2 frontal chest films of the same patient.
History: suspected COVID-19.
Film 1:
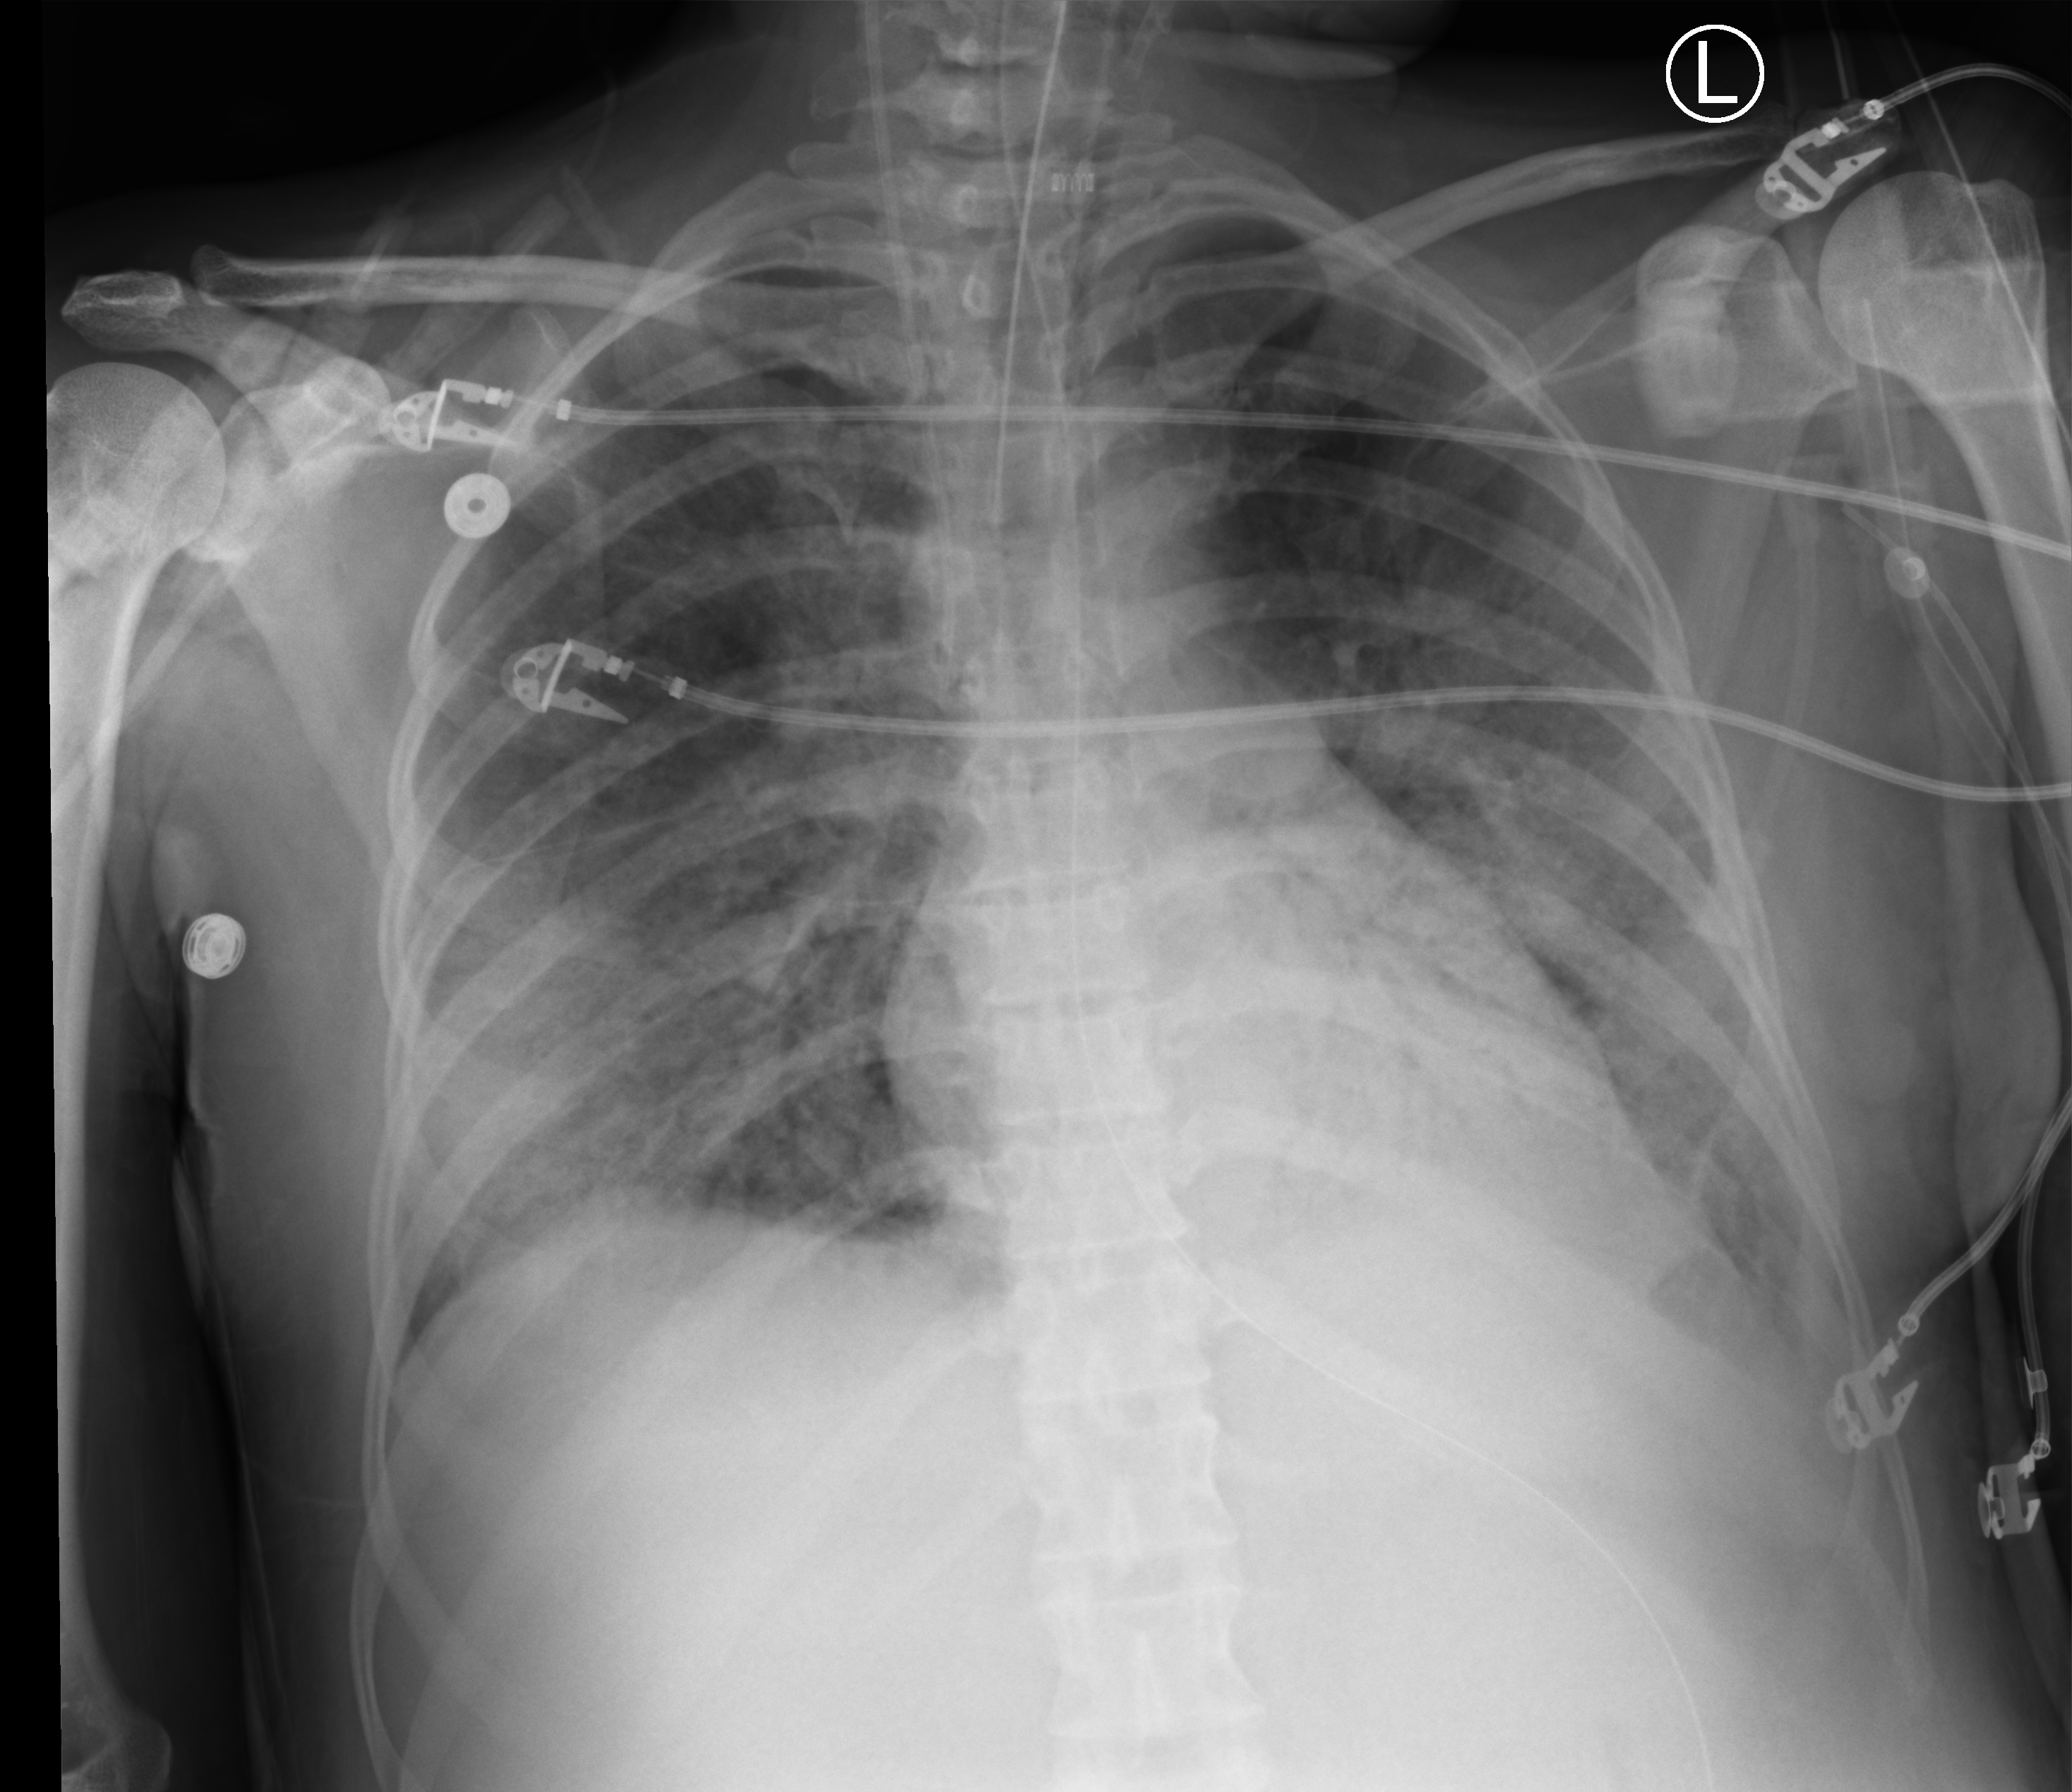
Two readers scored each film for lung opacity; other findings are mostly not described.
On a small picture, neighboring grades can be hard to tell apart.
Right lung: mixed opacity, mostly ground-glass, involving 51–75%. Left lung: mixed opacity, mostly ground-glass, involving 51–75%.
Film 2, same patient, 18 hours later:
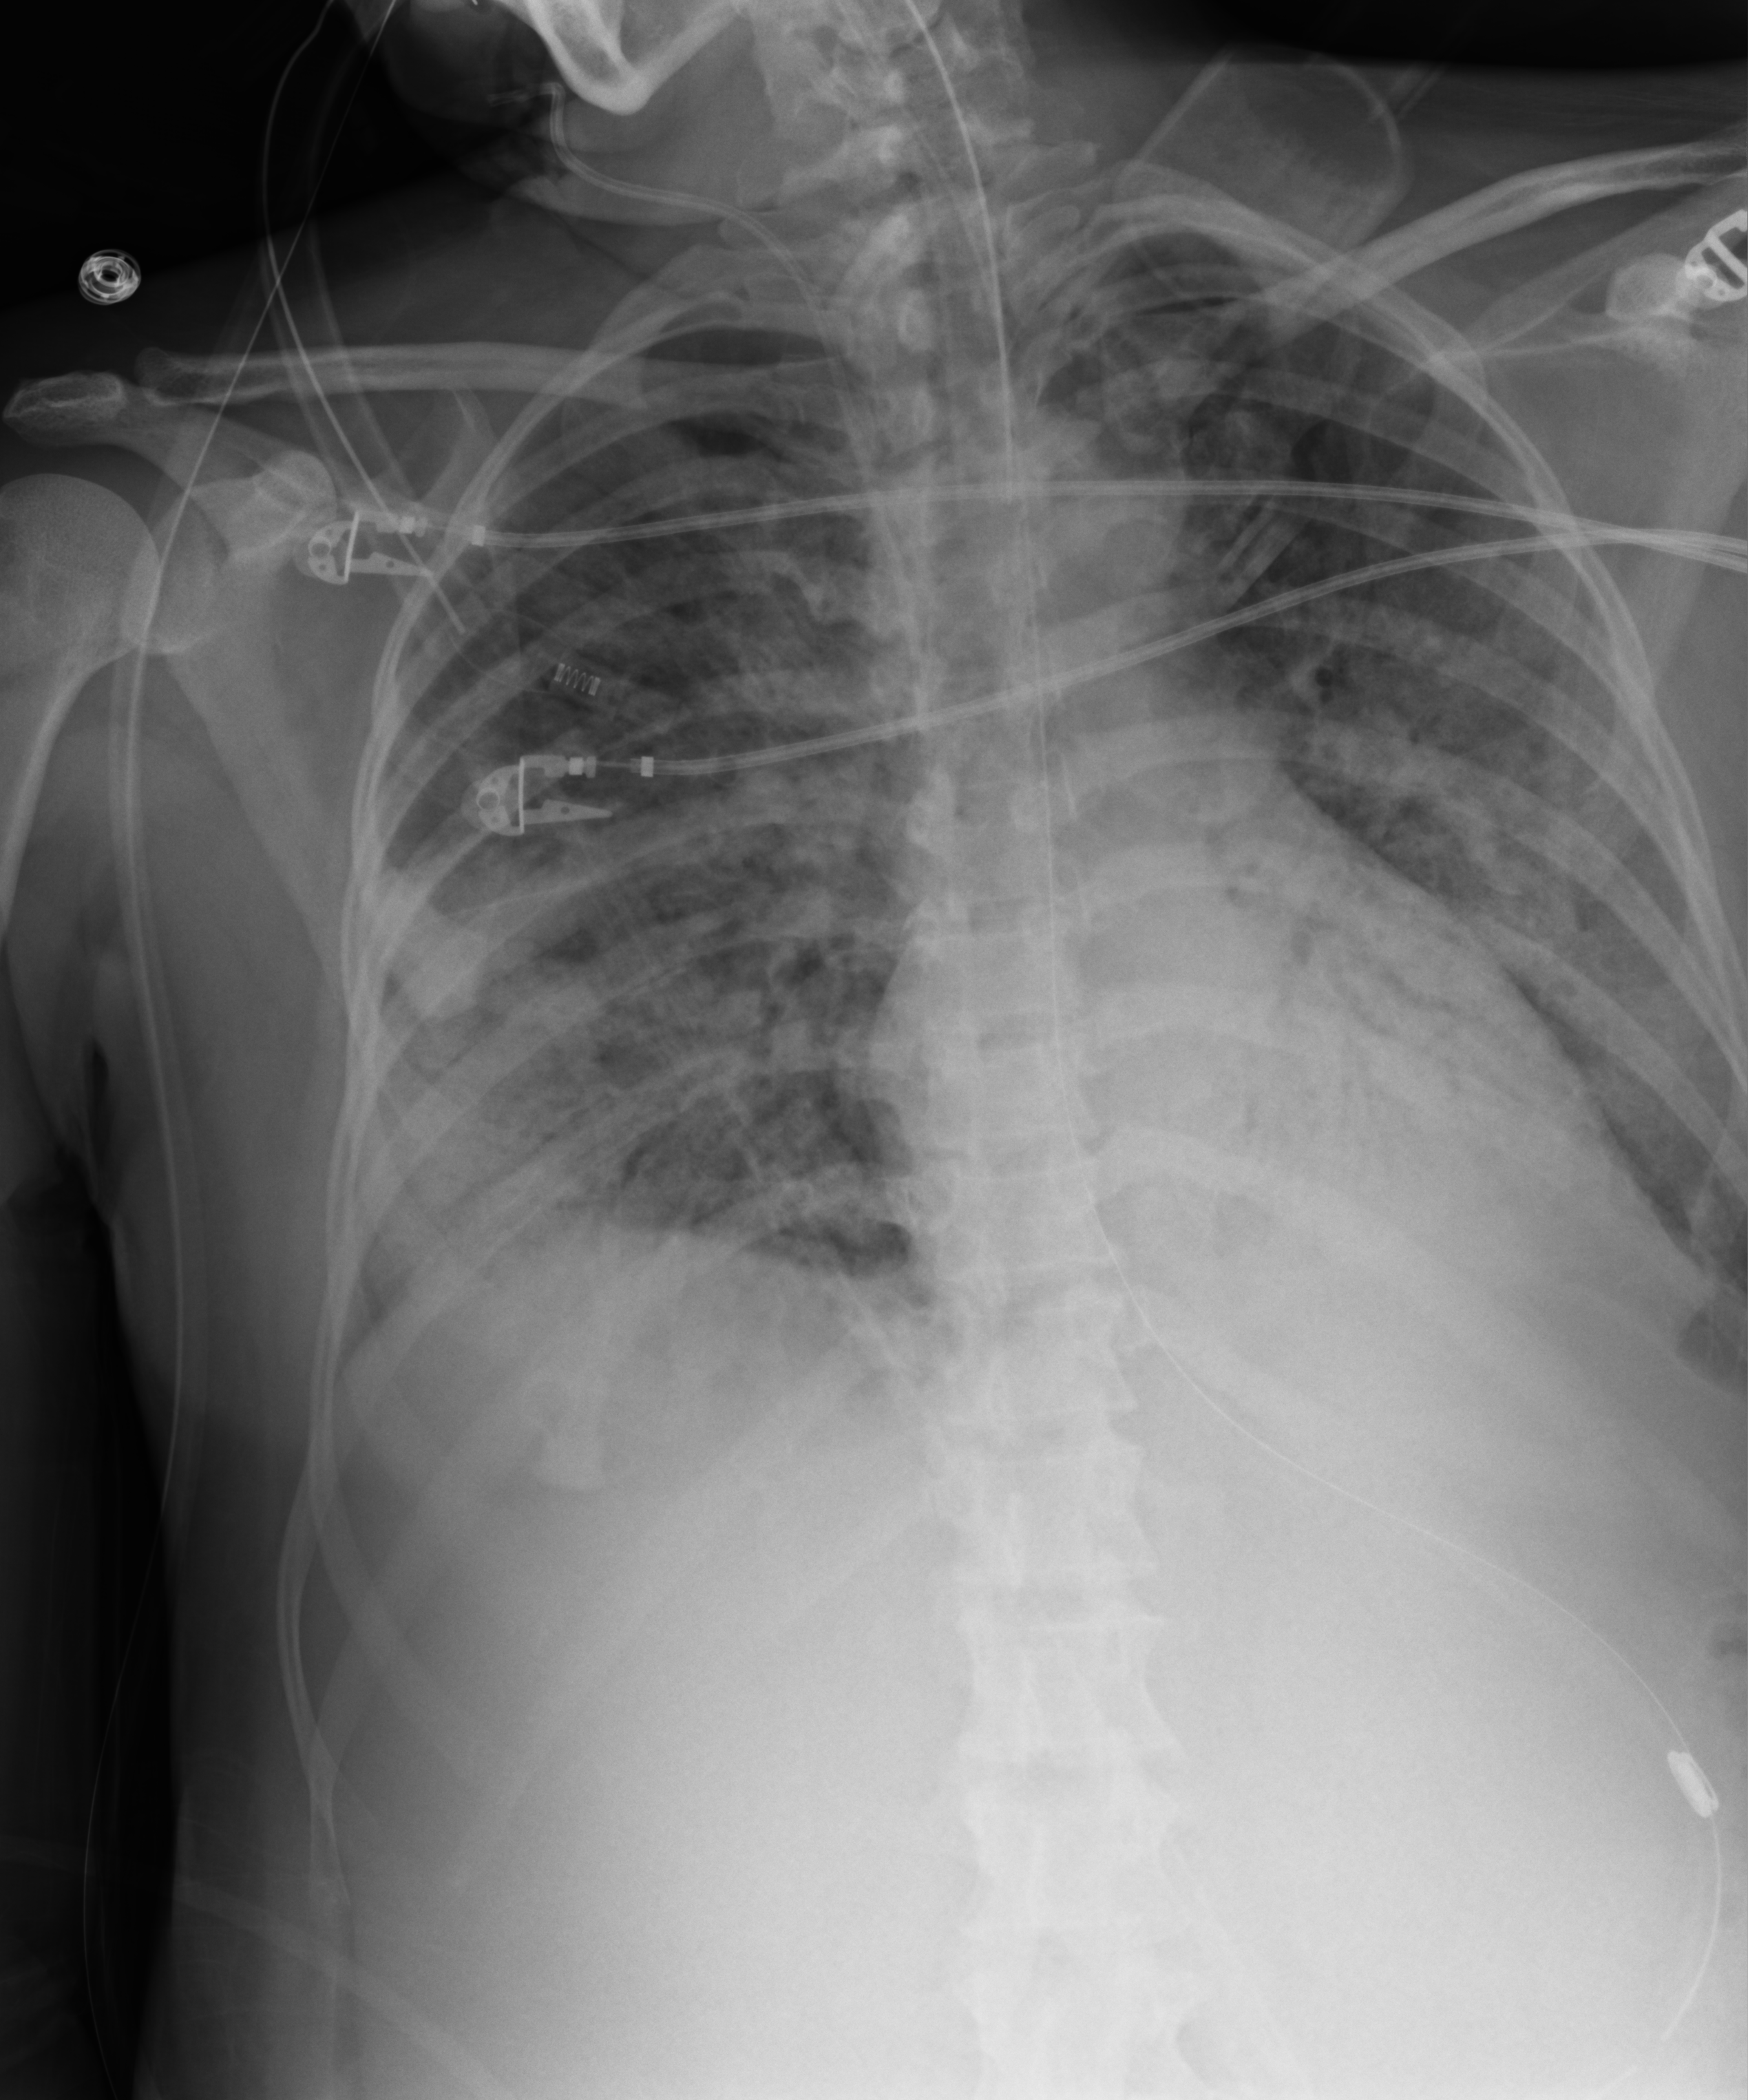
Right lung: mixed opacity, mostly ground-glass, involving 51–100% (readers differ). Left lung: mixed opacity, mostly ground-glass, involving 51–75%.
From the first film to the last, mean total extent rose from 6 to 6.5 of 8.